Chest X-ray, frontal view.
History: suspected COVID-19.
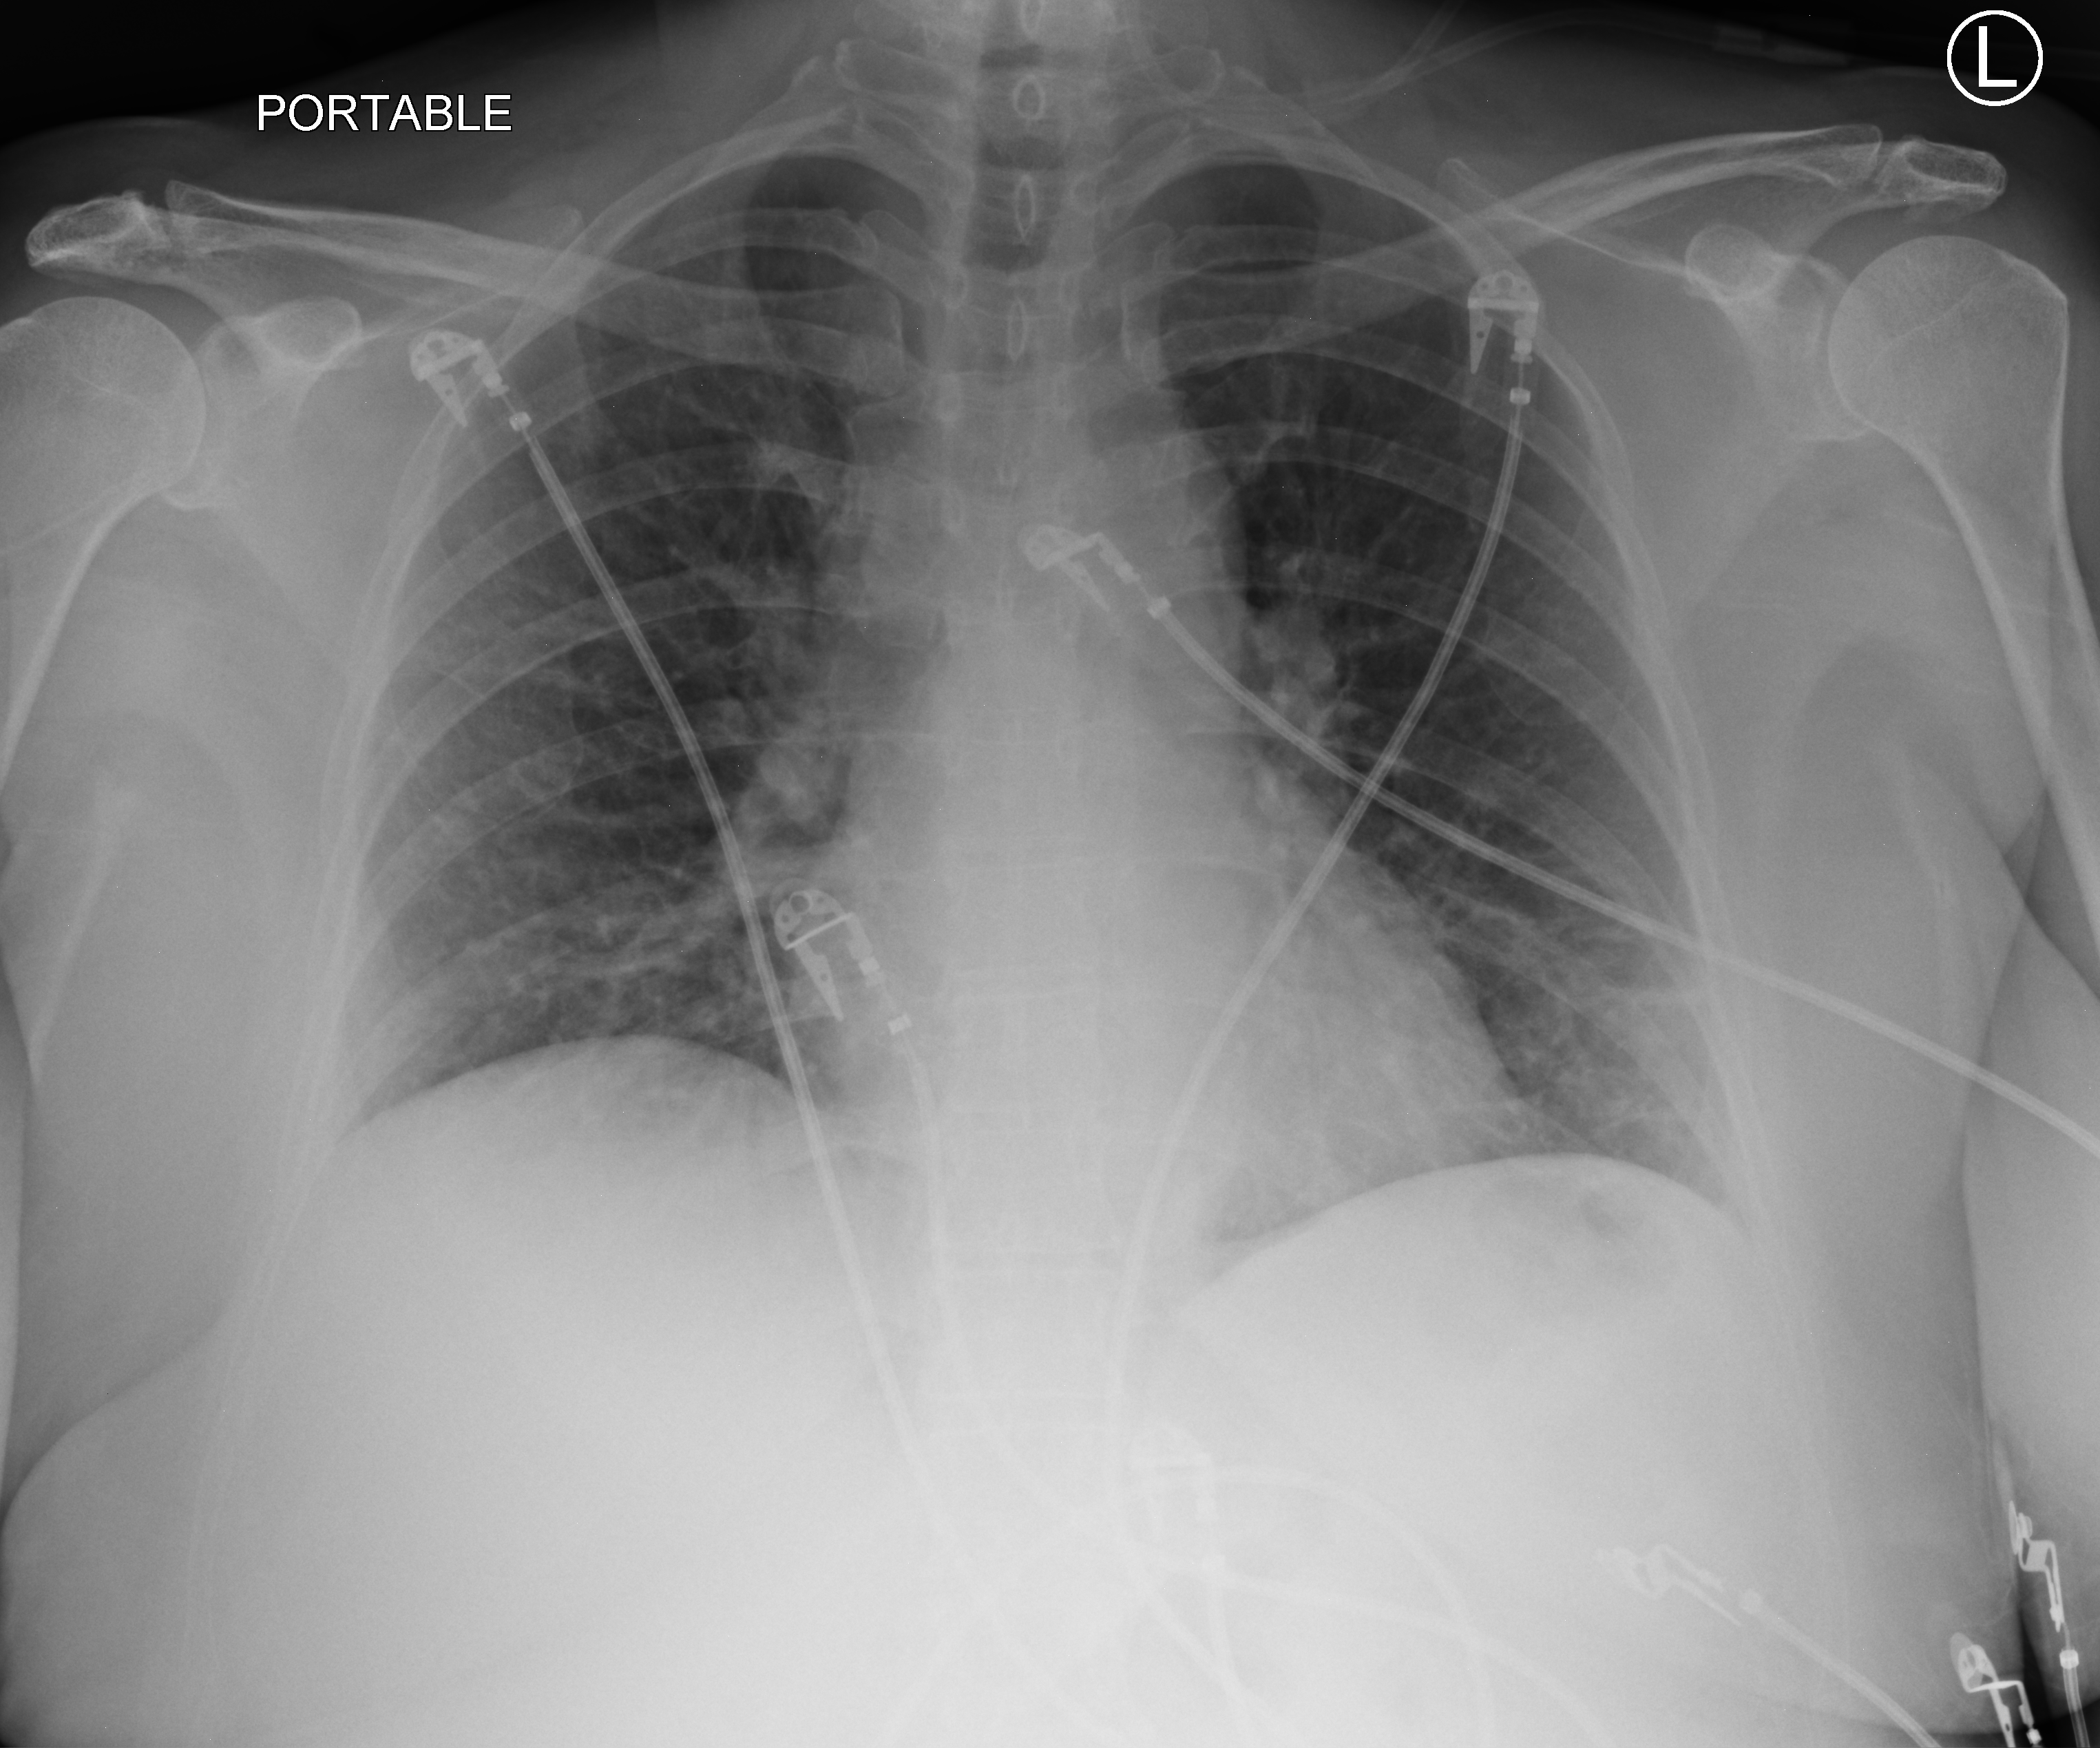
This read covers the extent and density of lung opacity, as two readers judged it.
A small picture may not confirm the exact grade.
Right lung: clear. Left lung: clear to one reader; mixed opacity, mostly ground-glass involving under 25% to the other.